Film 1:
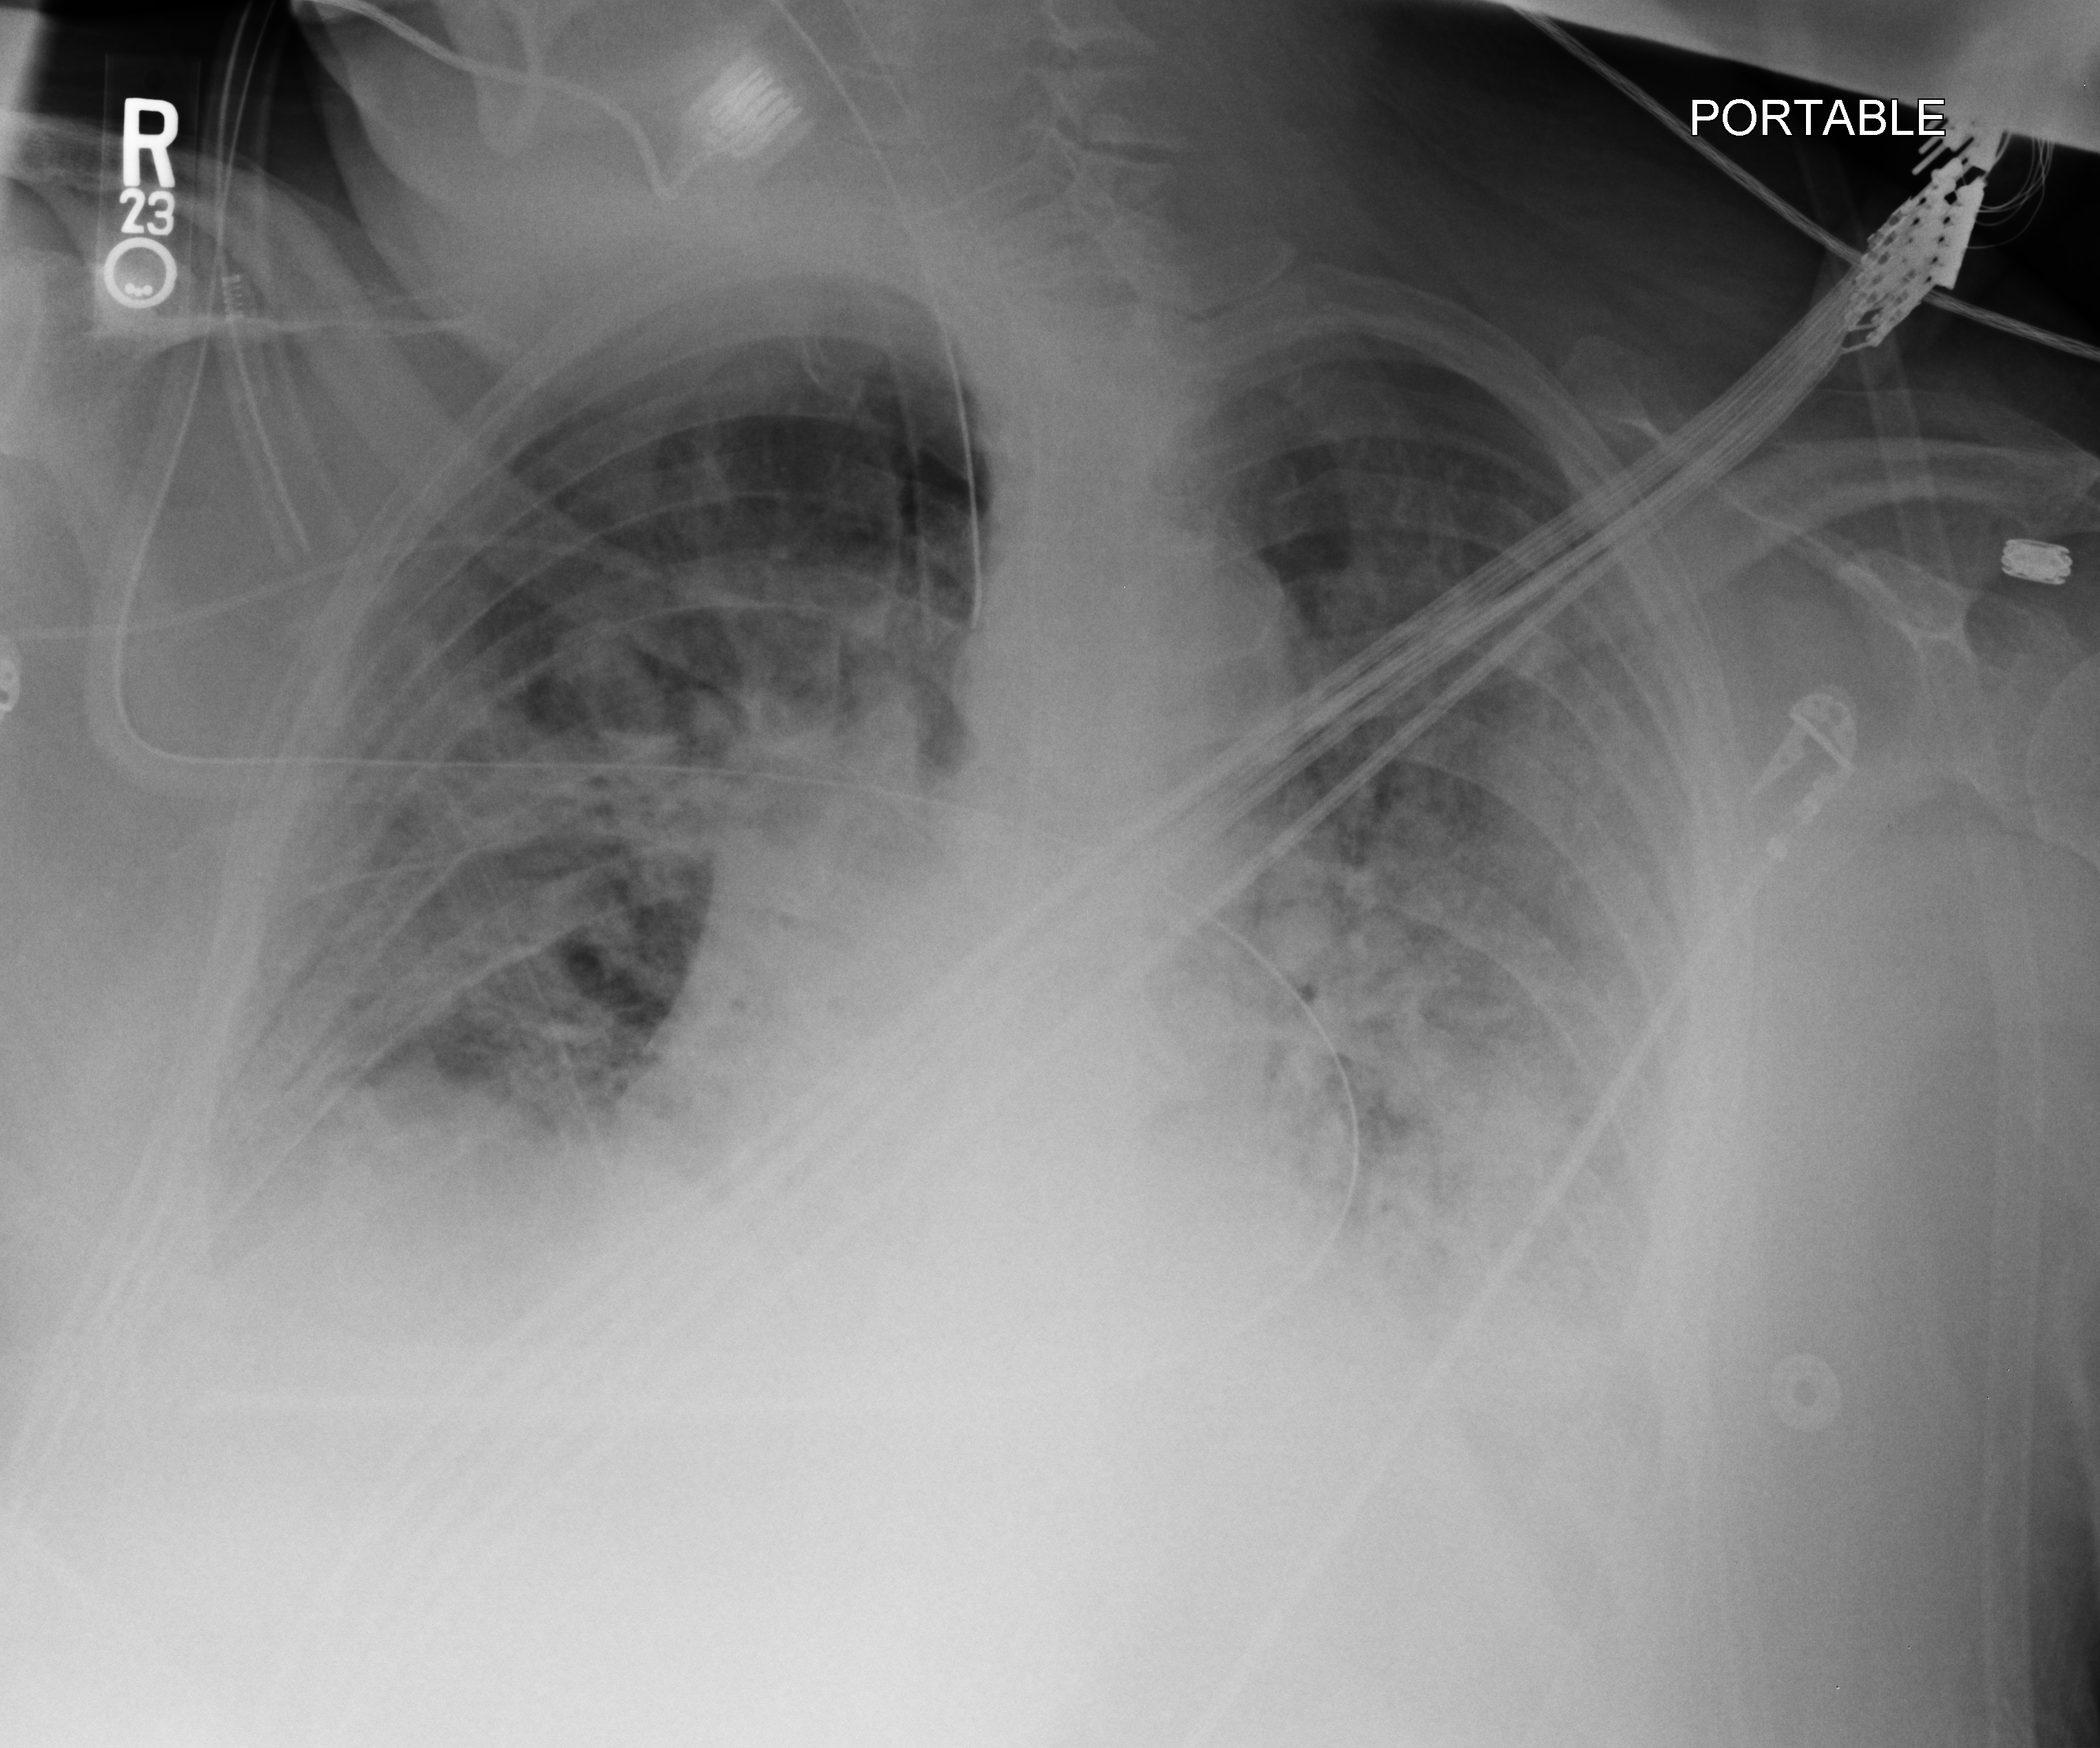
Chest X-ray, frontal view.
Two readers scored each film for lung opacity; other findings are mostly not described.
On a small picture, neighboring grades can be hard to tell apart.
Right lung: one reader saw ground-glass opacity, involving 51–75%; the other saw mixed opacity, mostly ground-glass, involving 51–75%. Left lung: mixed opacity, mostly consolidation, involving 51–75%.
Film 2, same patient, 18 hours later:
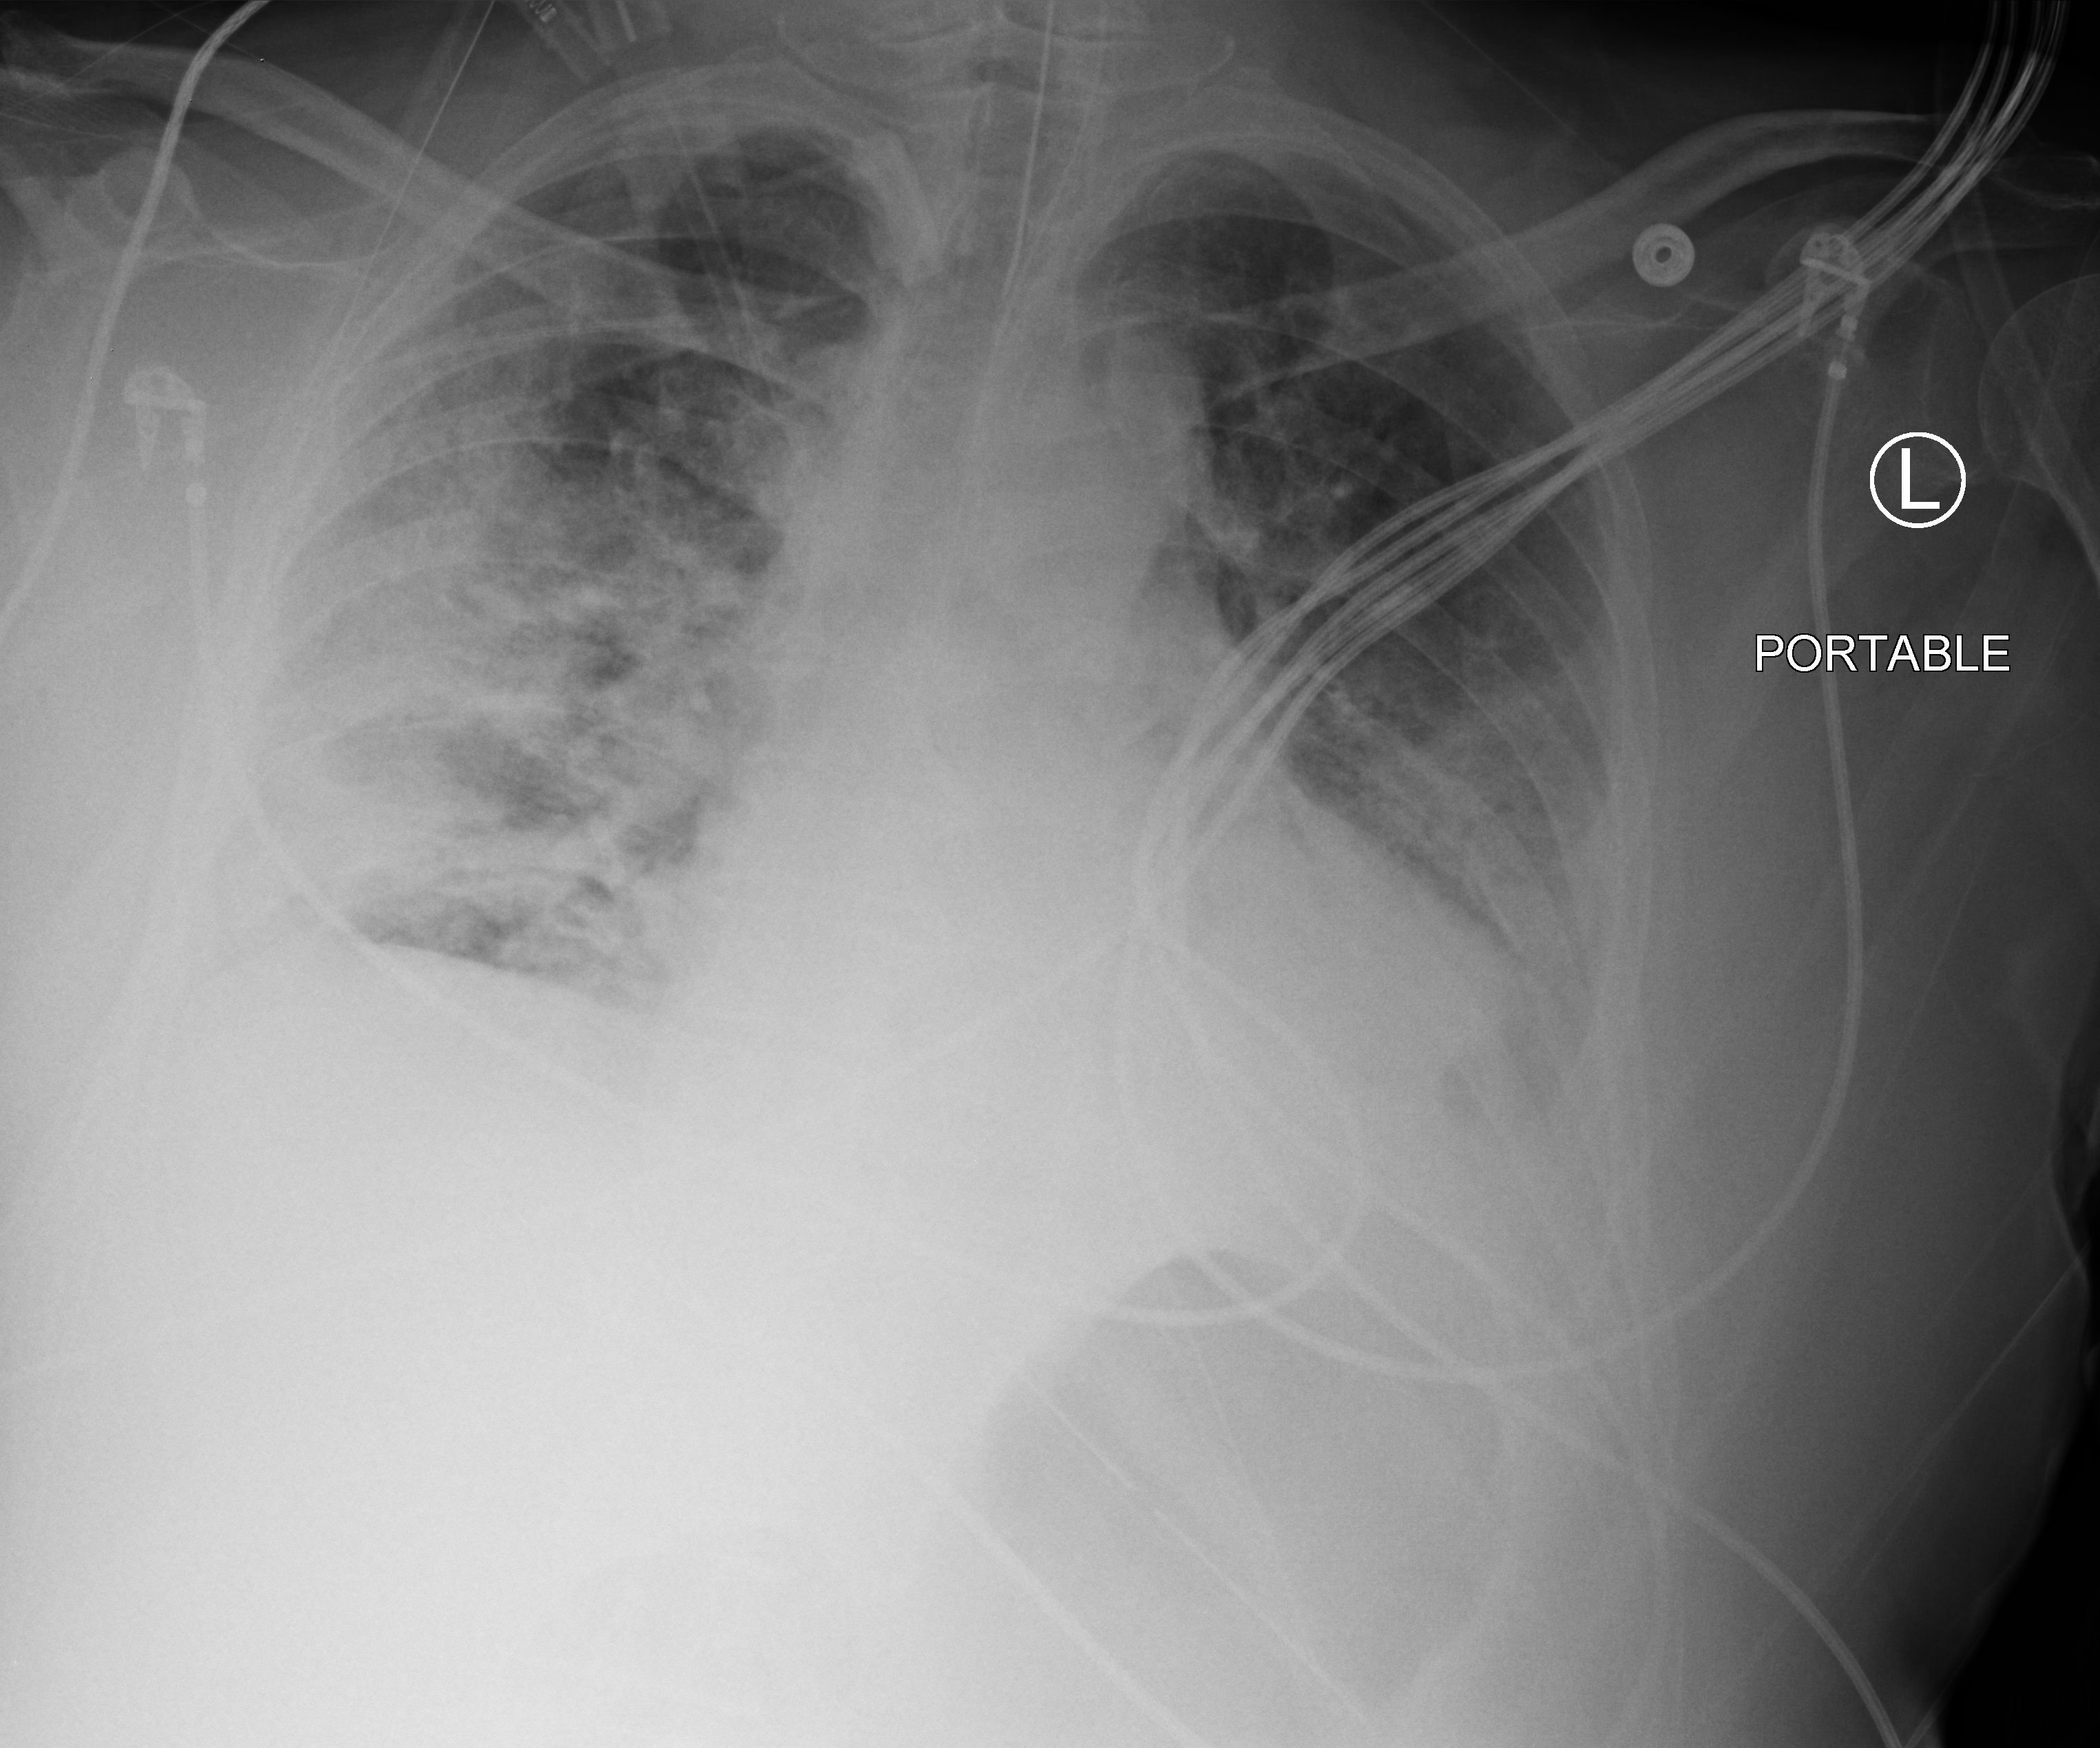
Right lung: mixed opacity, mostly consolidation, involving 51–75%. Left lung: mixed opacity, mostly consolidation, involving 25–75% (readers differ).
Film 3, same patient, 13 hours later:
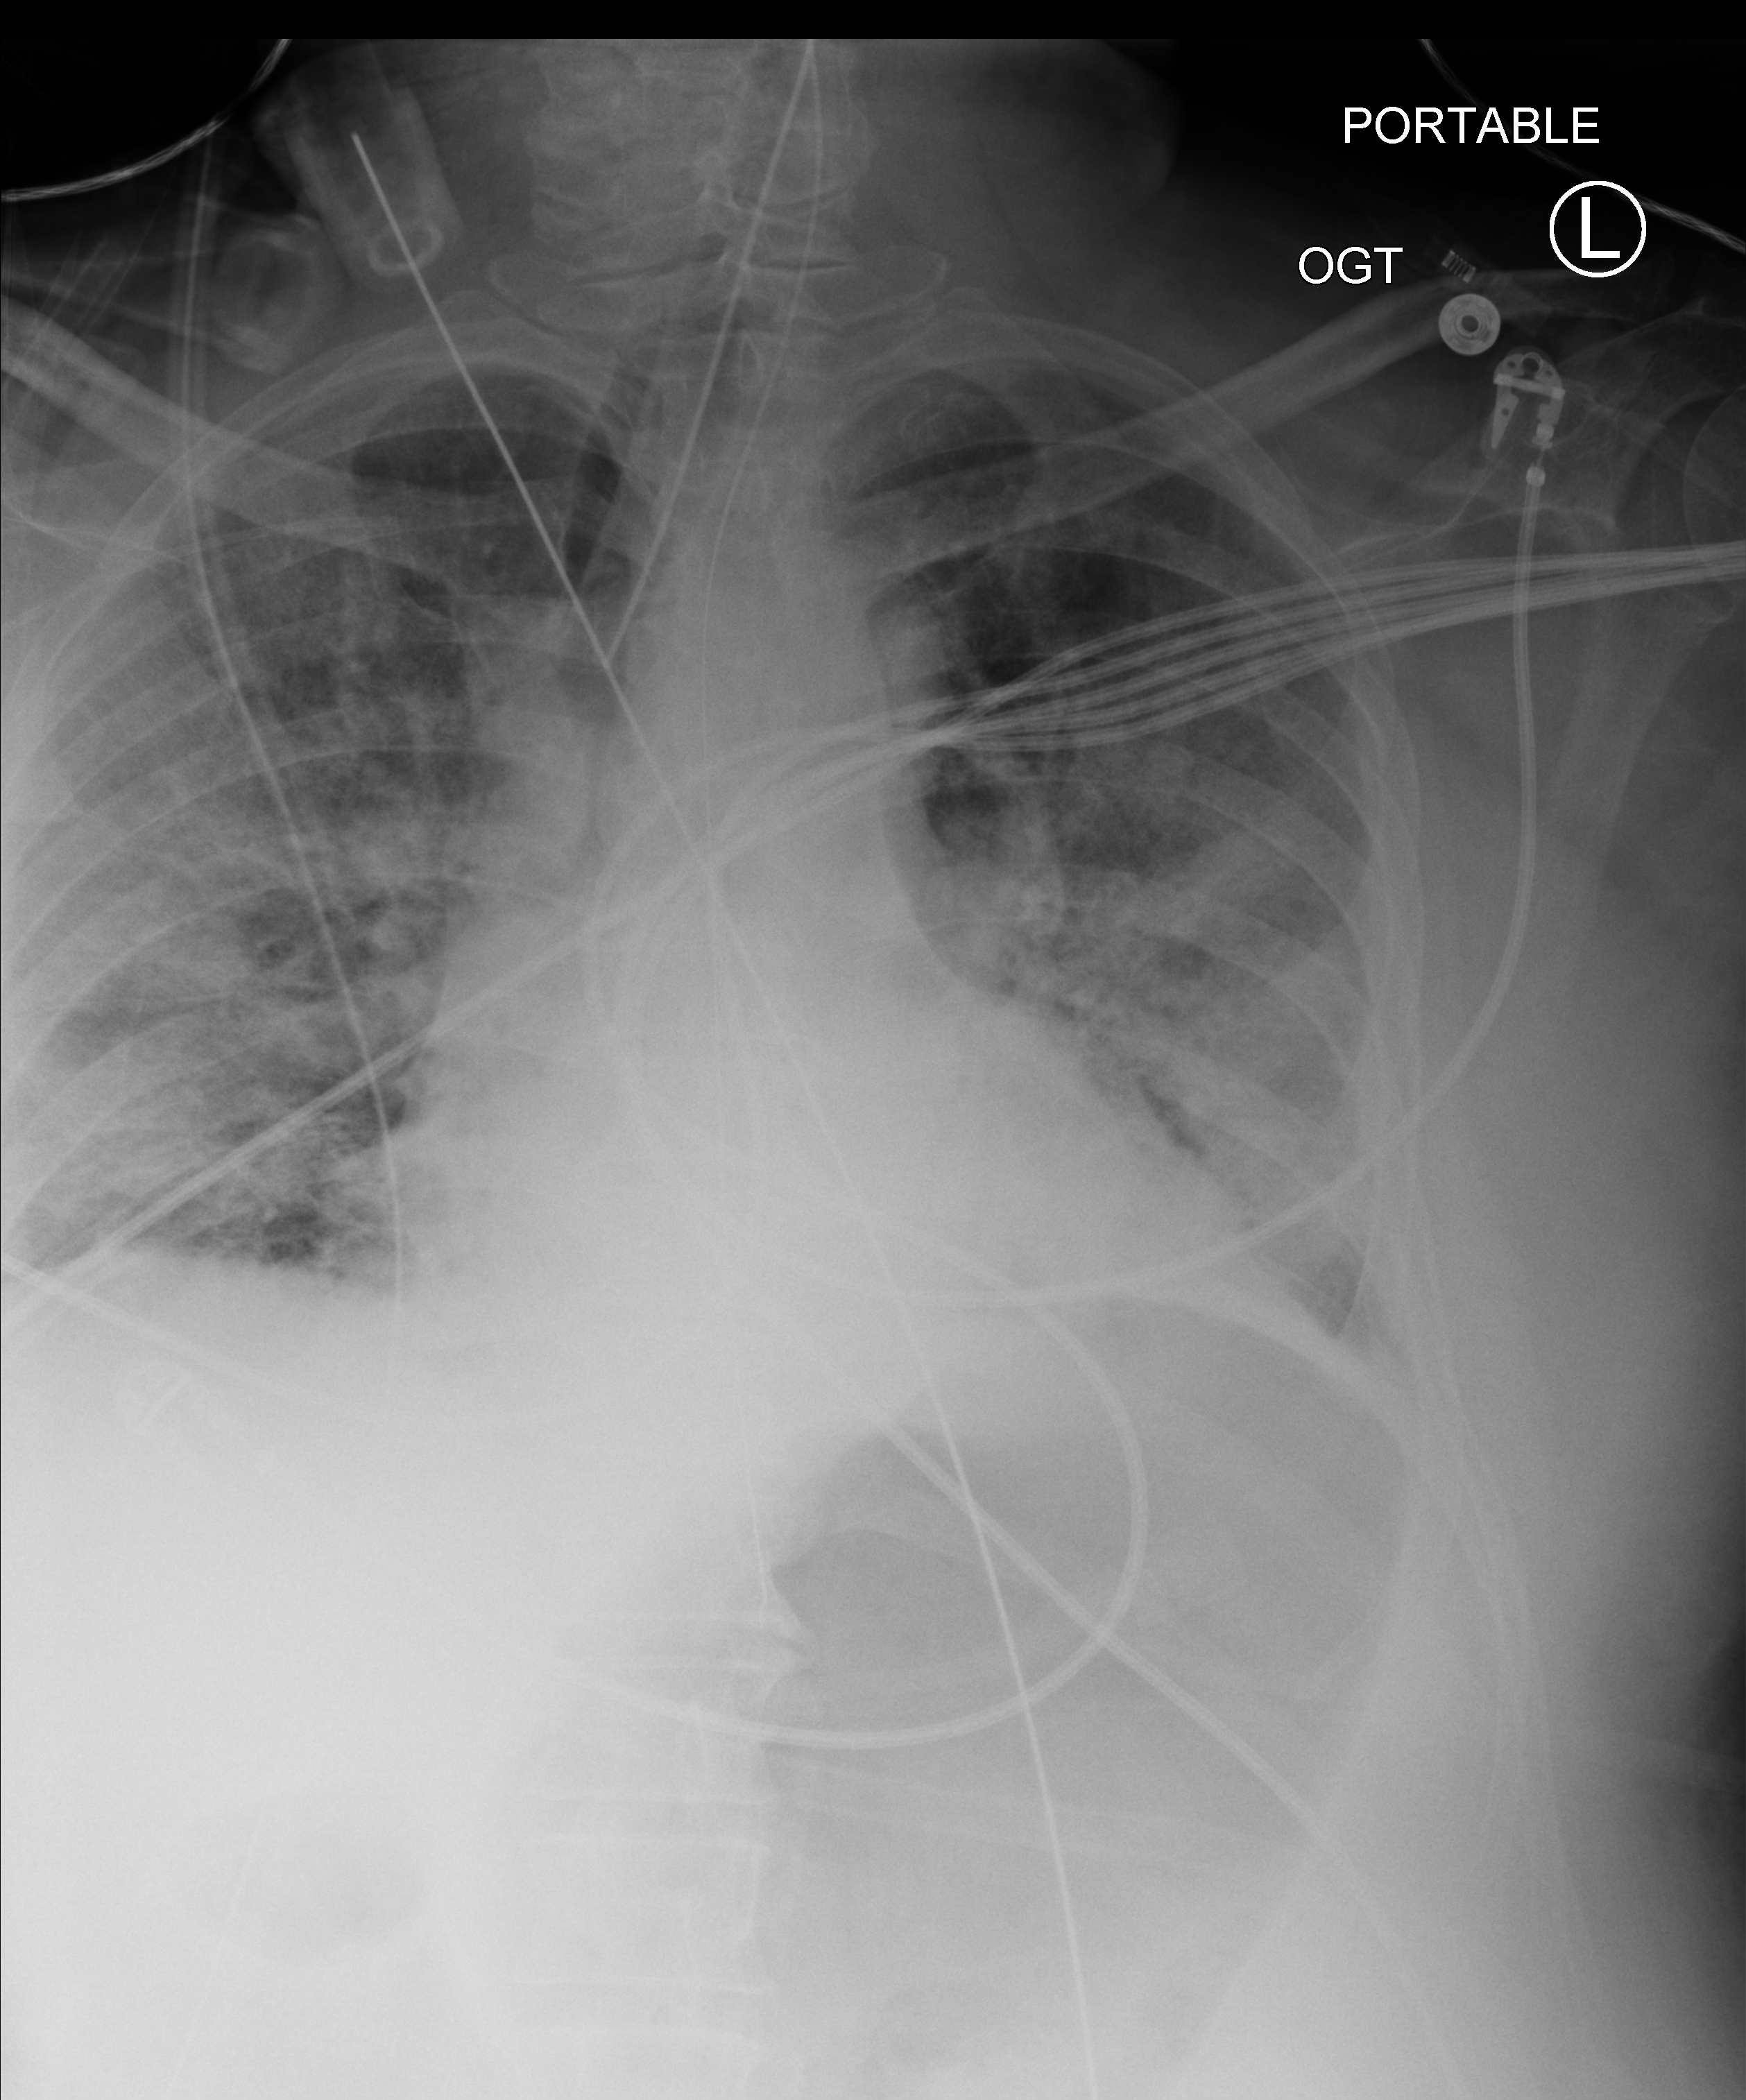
Right lung: one reader saw ground-glass opacity, involving over 75%; the other saw mixed opacity, mostly ground-glass, involving over 75%. Left lung: one reader saw mixed opacity, mostly consolidation, involving over 75%; the other saw mixed opacity, mostly consolidation, involving 25–50%.
From the first film to the last, mean total extent rose from 6 to 7 of 8.